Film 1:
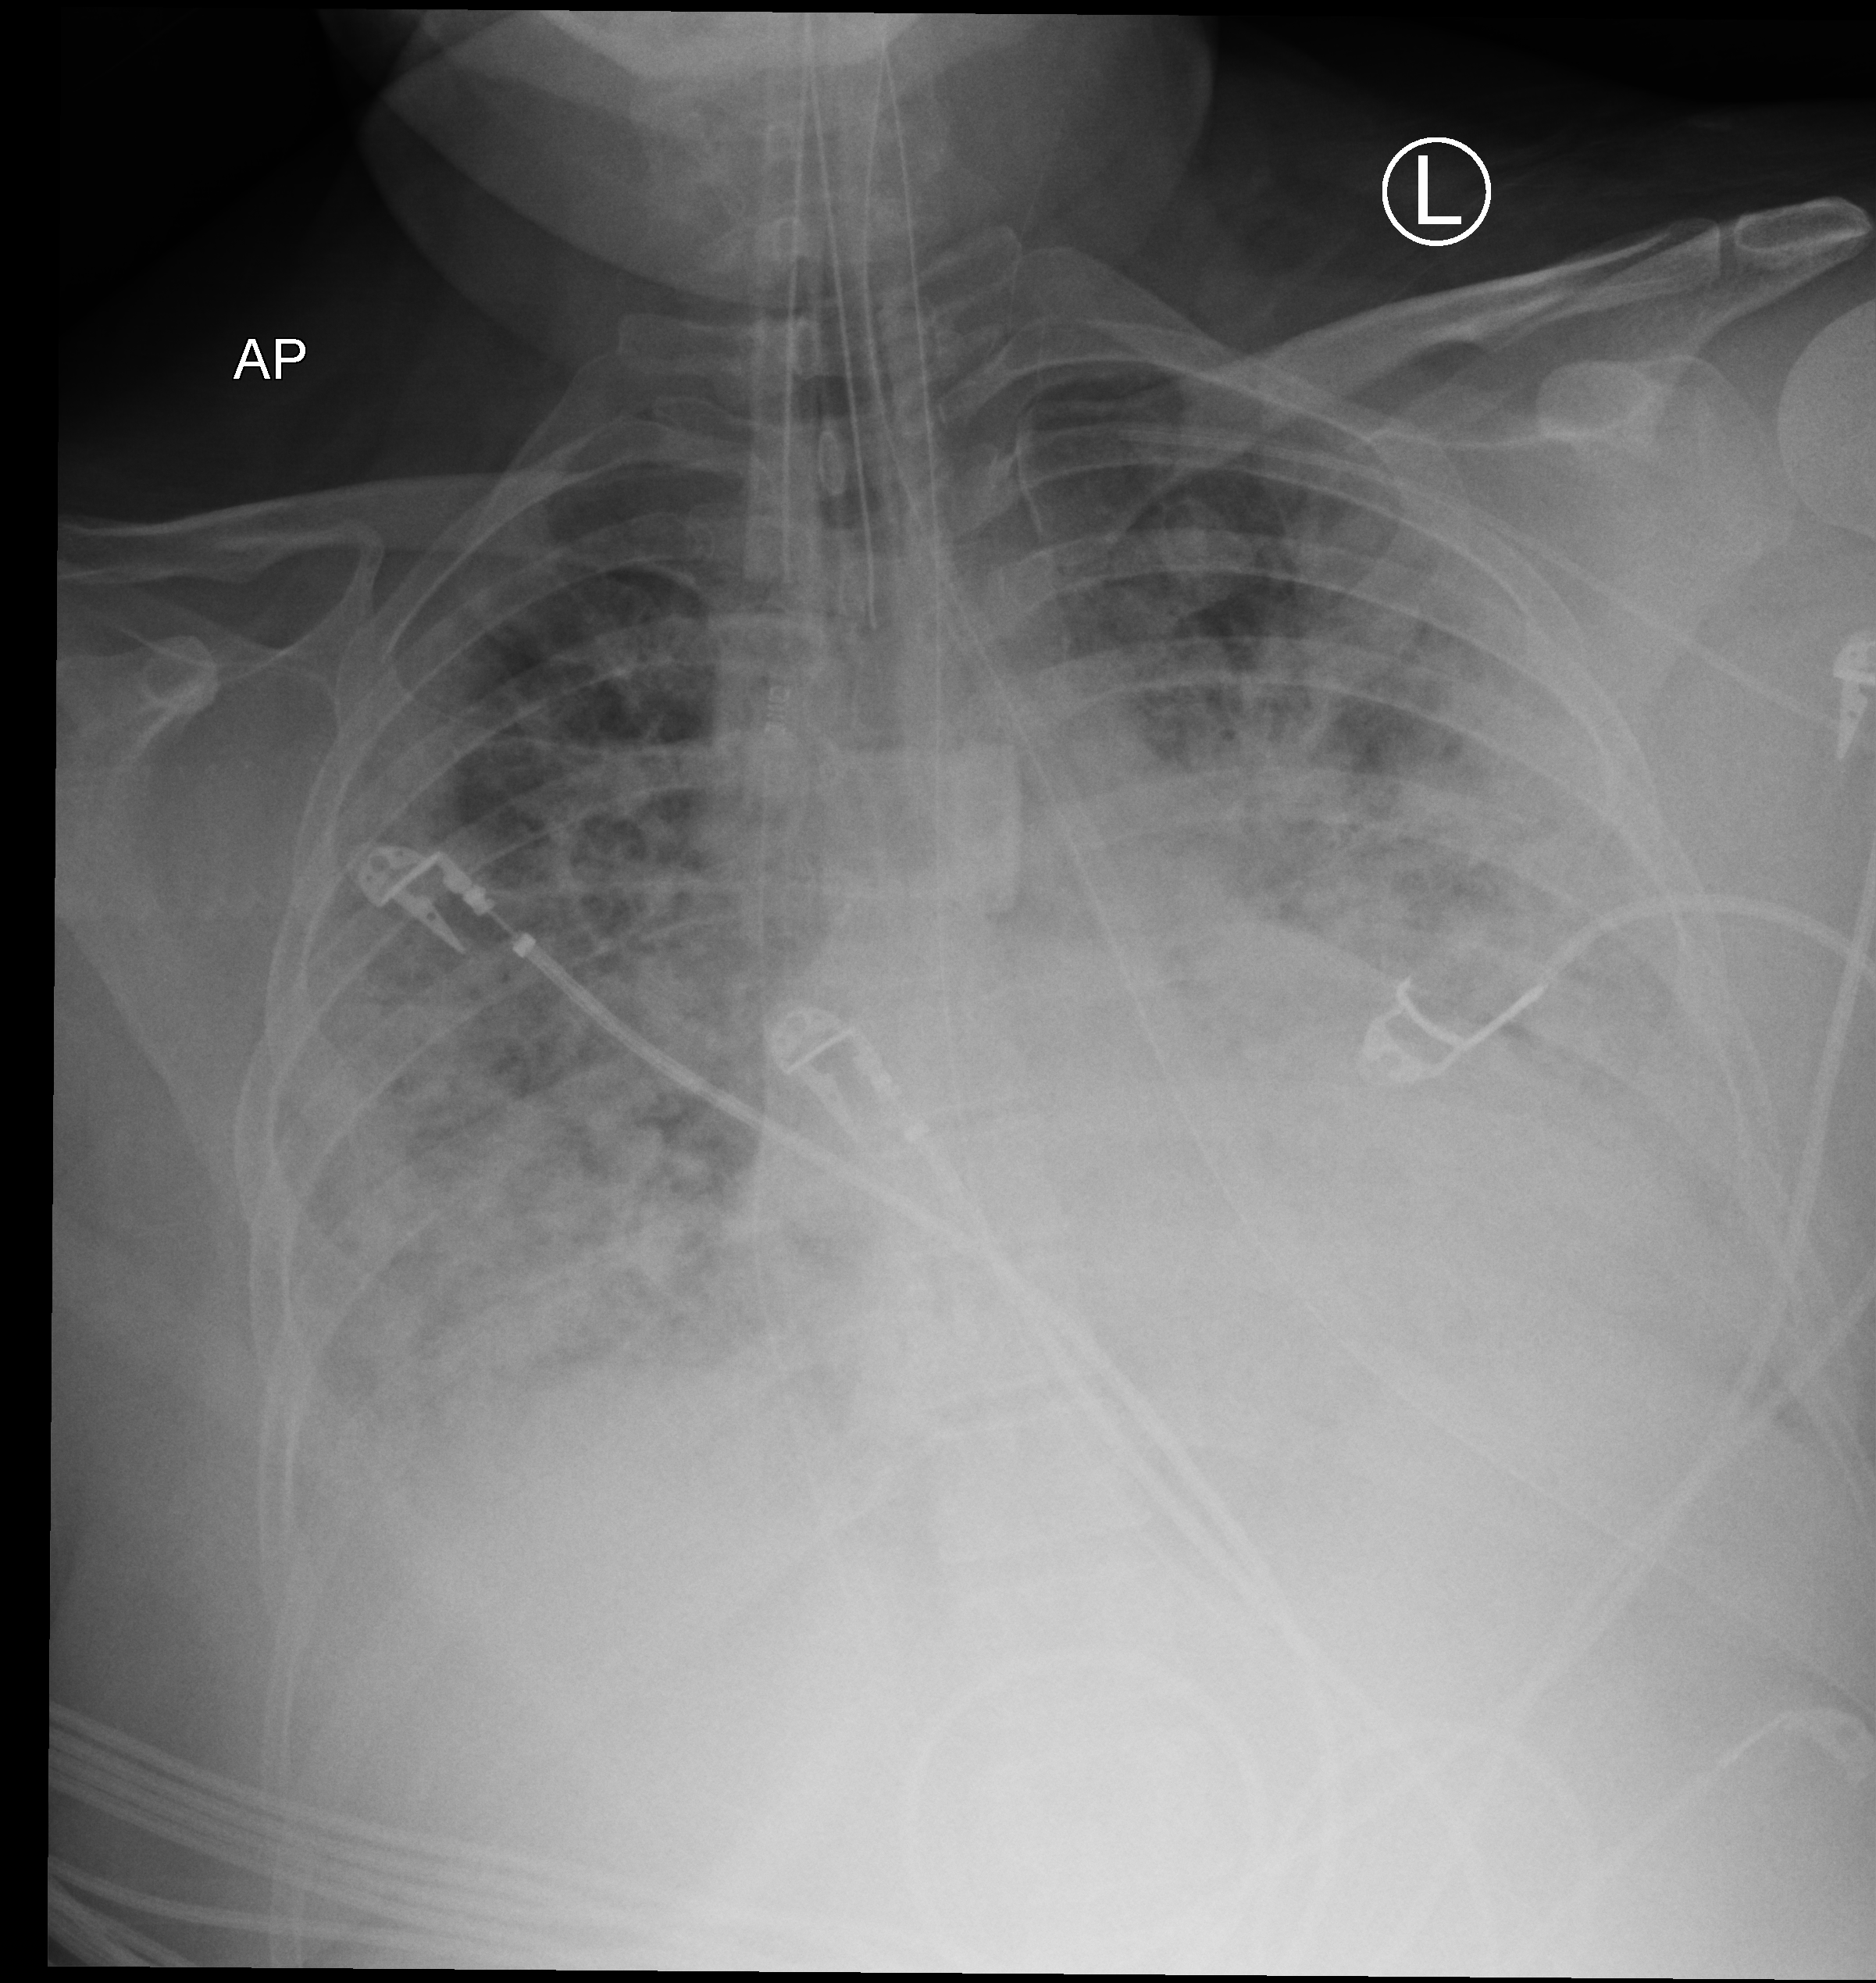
Chest X-ray, frontal view.
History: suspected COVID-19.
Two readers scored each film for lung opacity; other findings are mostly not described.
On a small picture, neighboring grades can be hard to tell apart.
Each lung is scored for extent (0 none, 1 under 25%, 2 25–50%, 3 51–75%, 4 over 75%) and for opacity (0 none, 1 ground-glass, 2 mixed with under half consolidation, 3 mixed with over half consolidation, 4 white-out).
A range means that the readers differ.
Right lung extent 4, opacity 3; left lung extent 4, opacity 4. Mean totals: extent 8 of 8, opacity 7 of 8.
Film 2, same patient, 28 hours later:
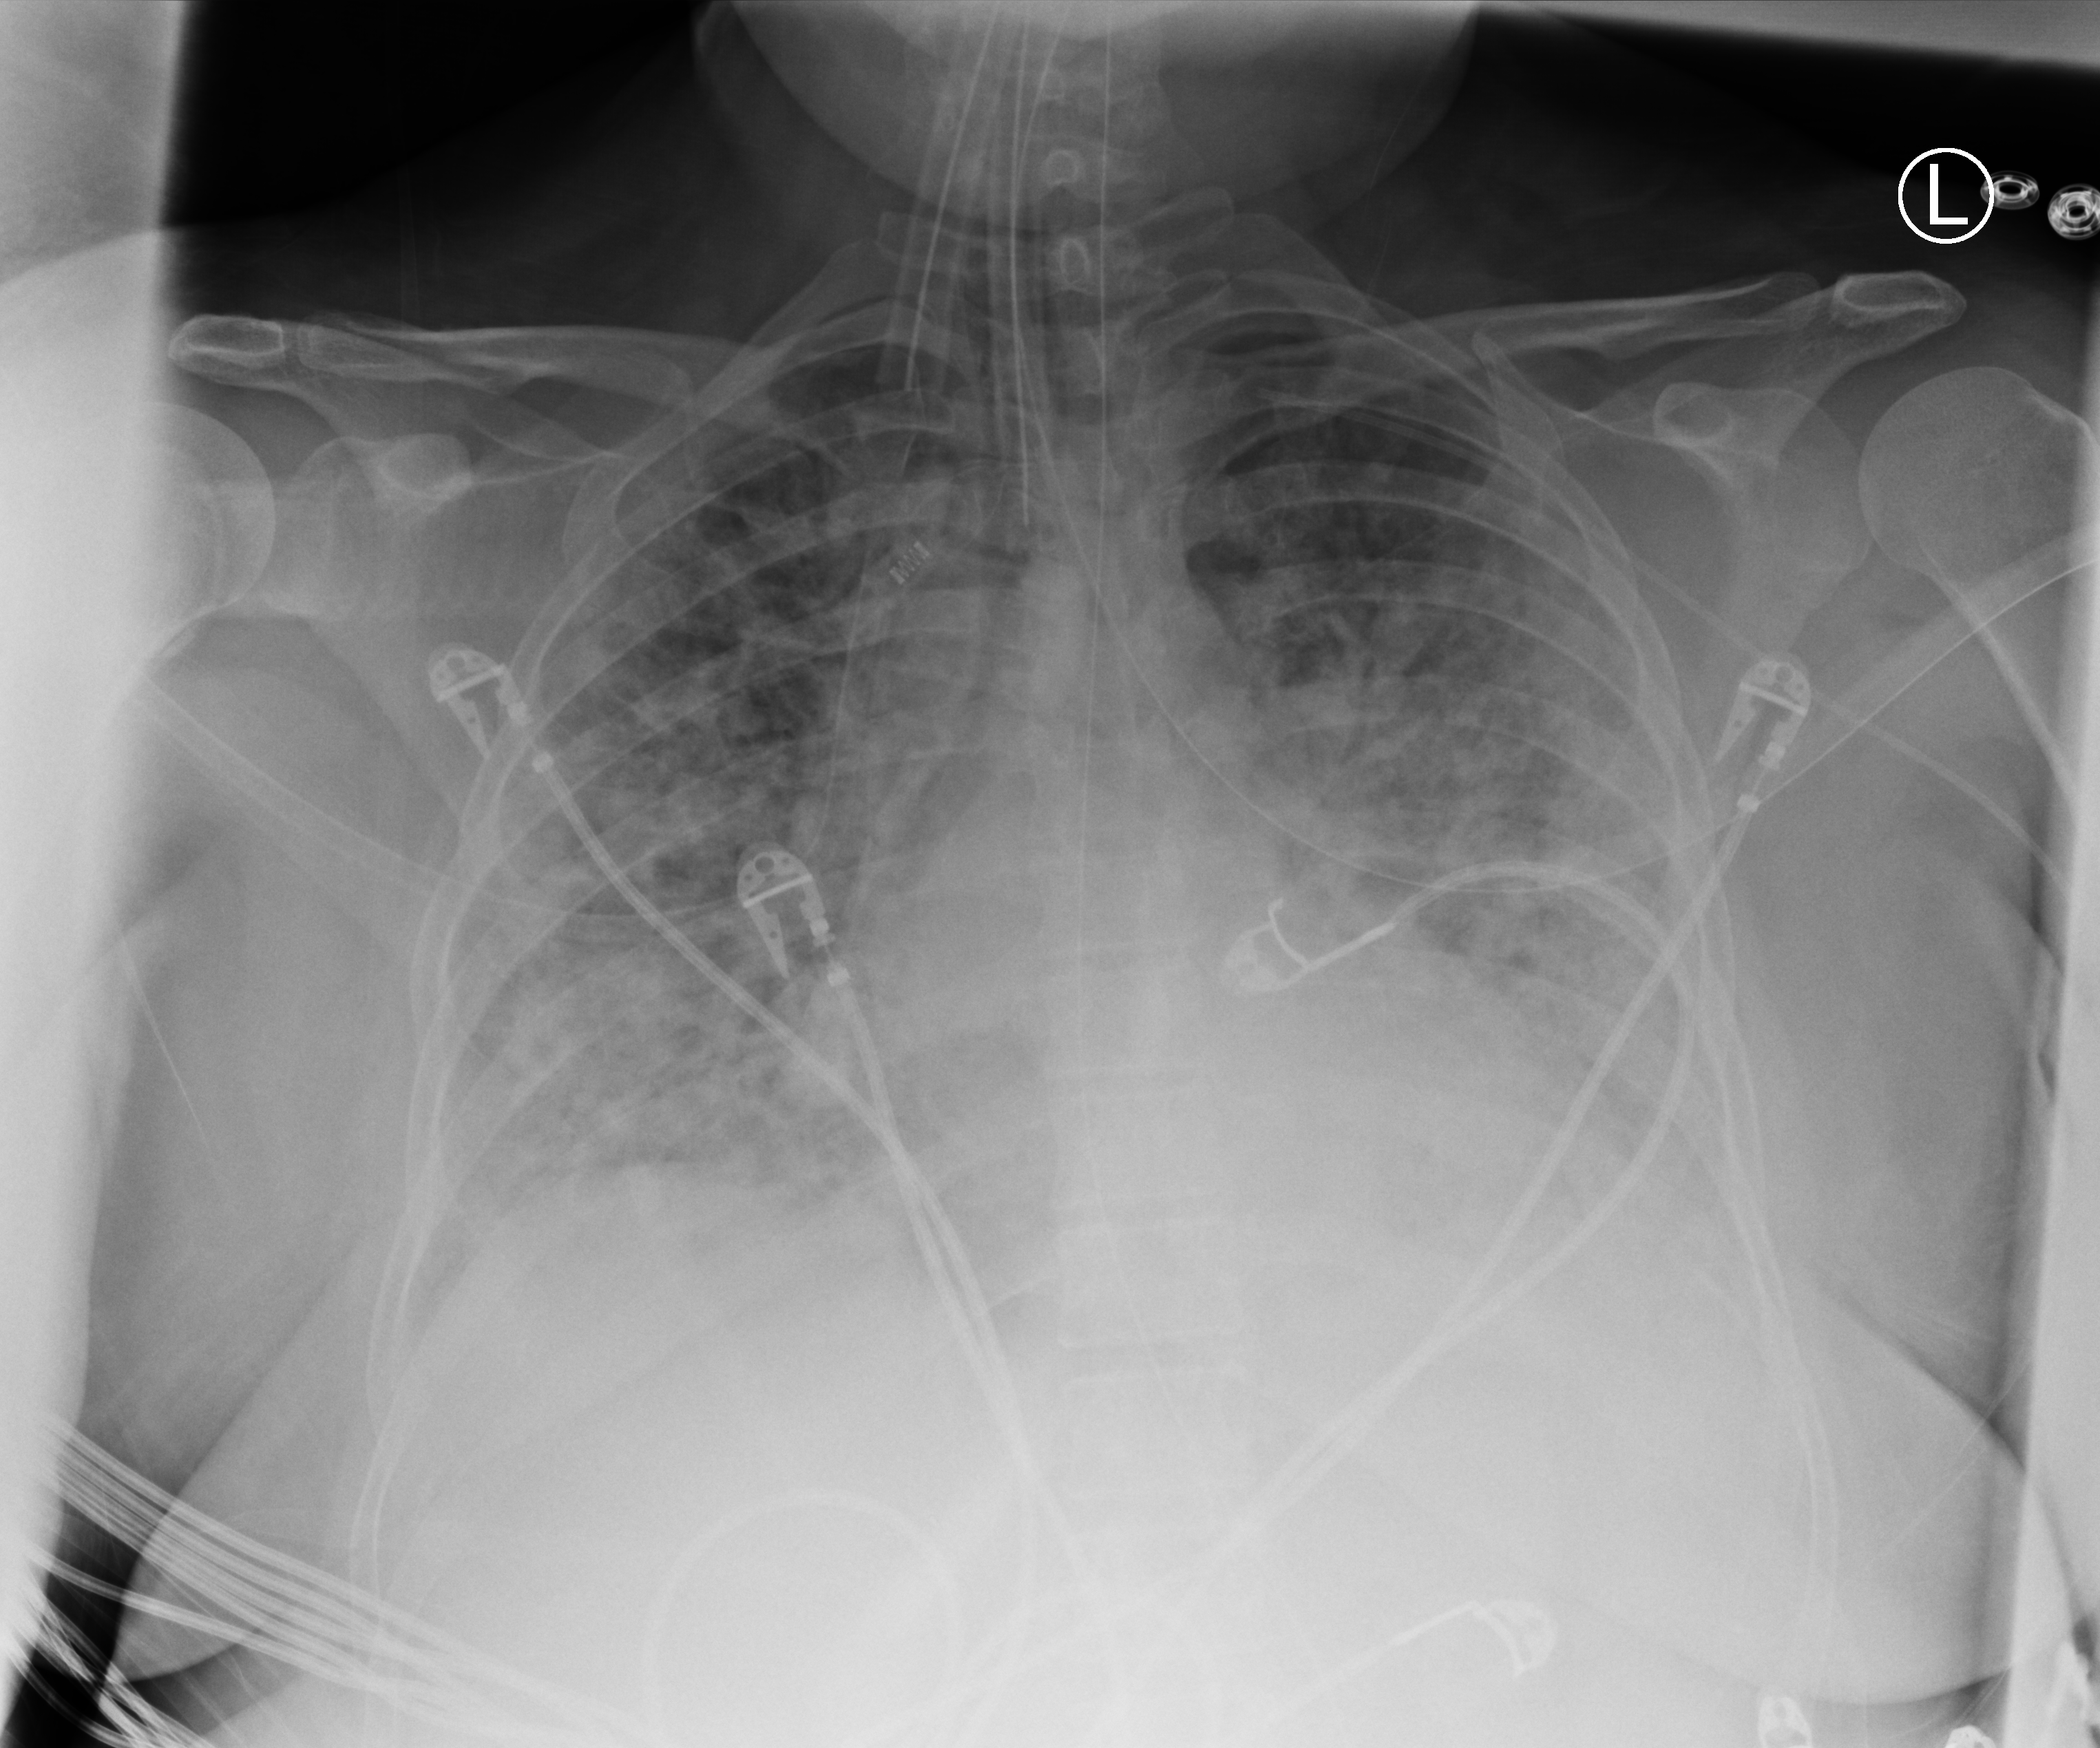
Right lung extent 4, opacity 3; left lung extent 4, opacity 4. Mean totals: extent 8 of 8, opacity 7 of 8.
Mean total extent is 8 of 8 on both the first and the last film.